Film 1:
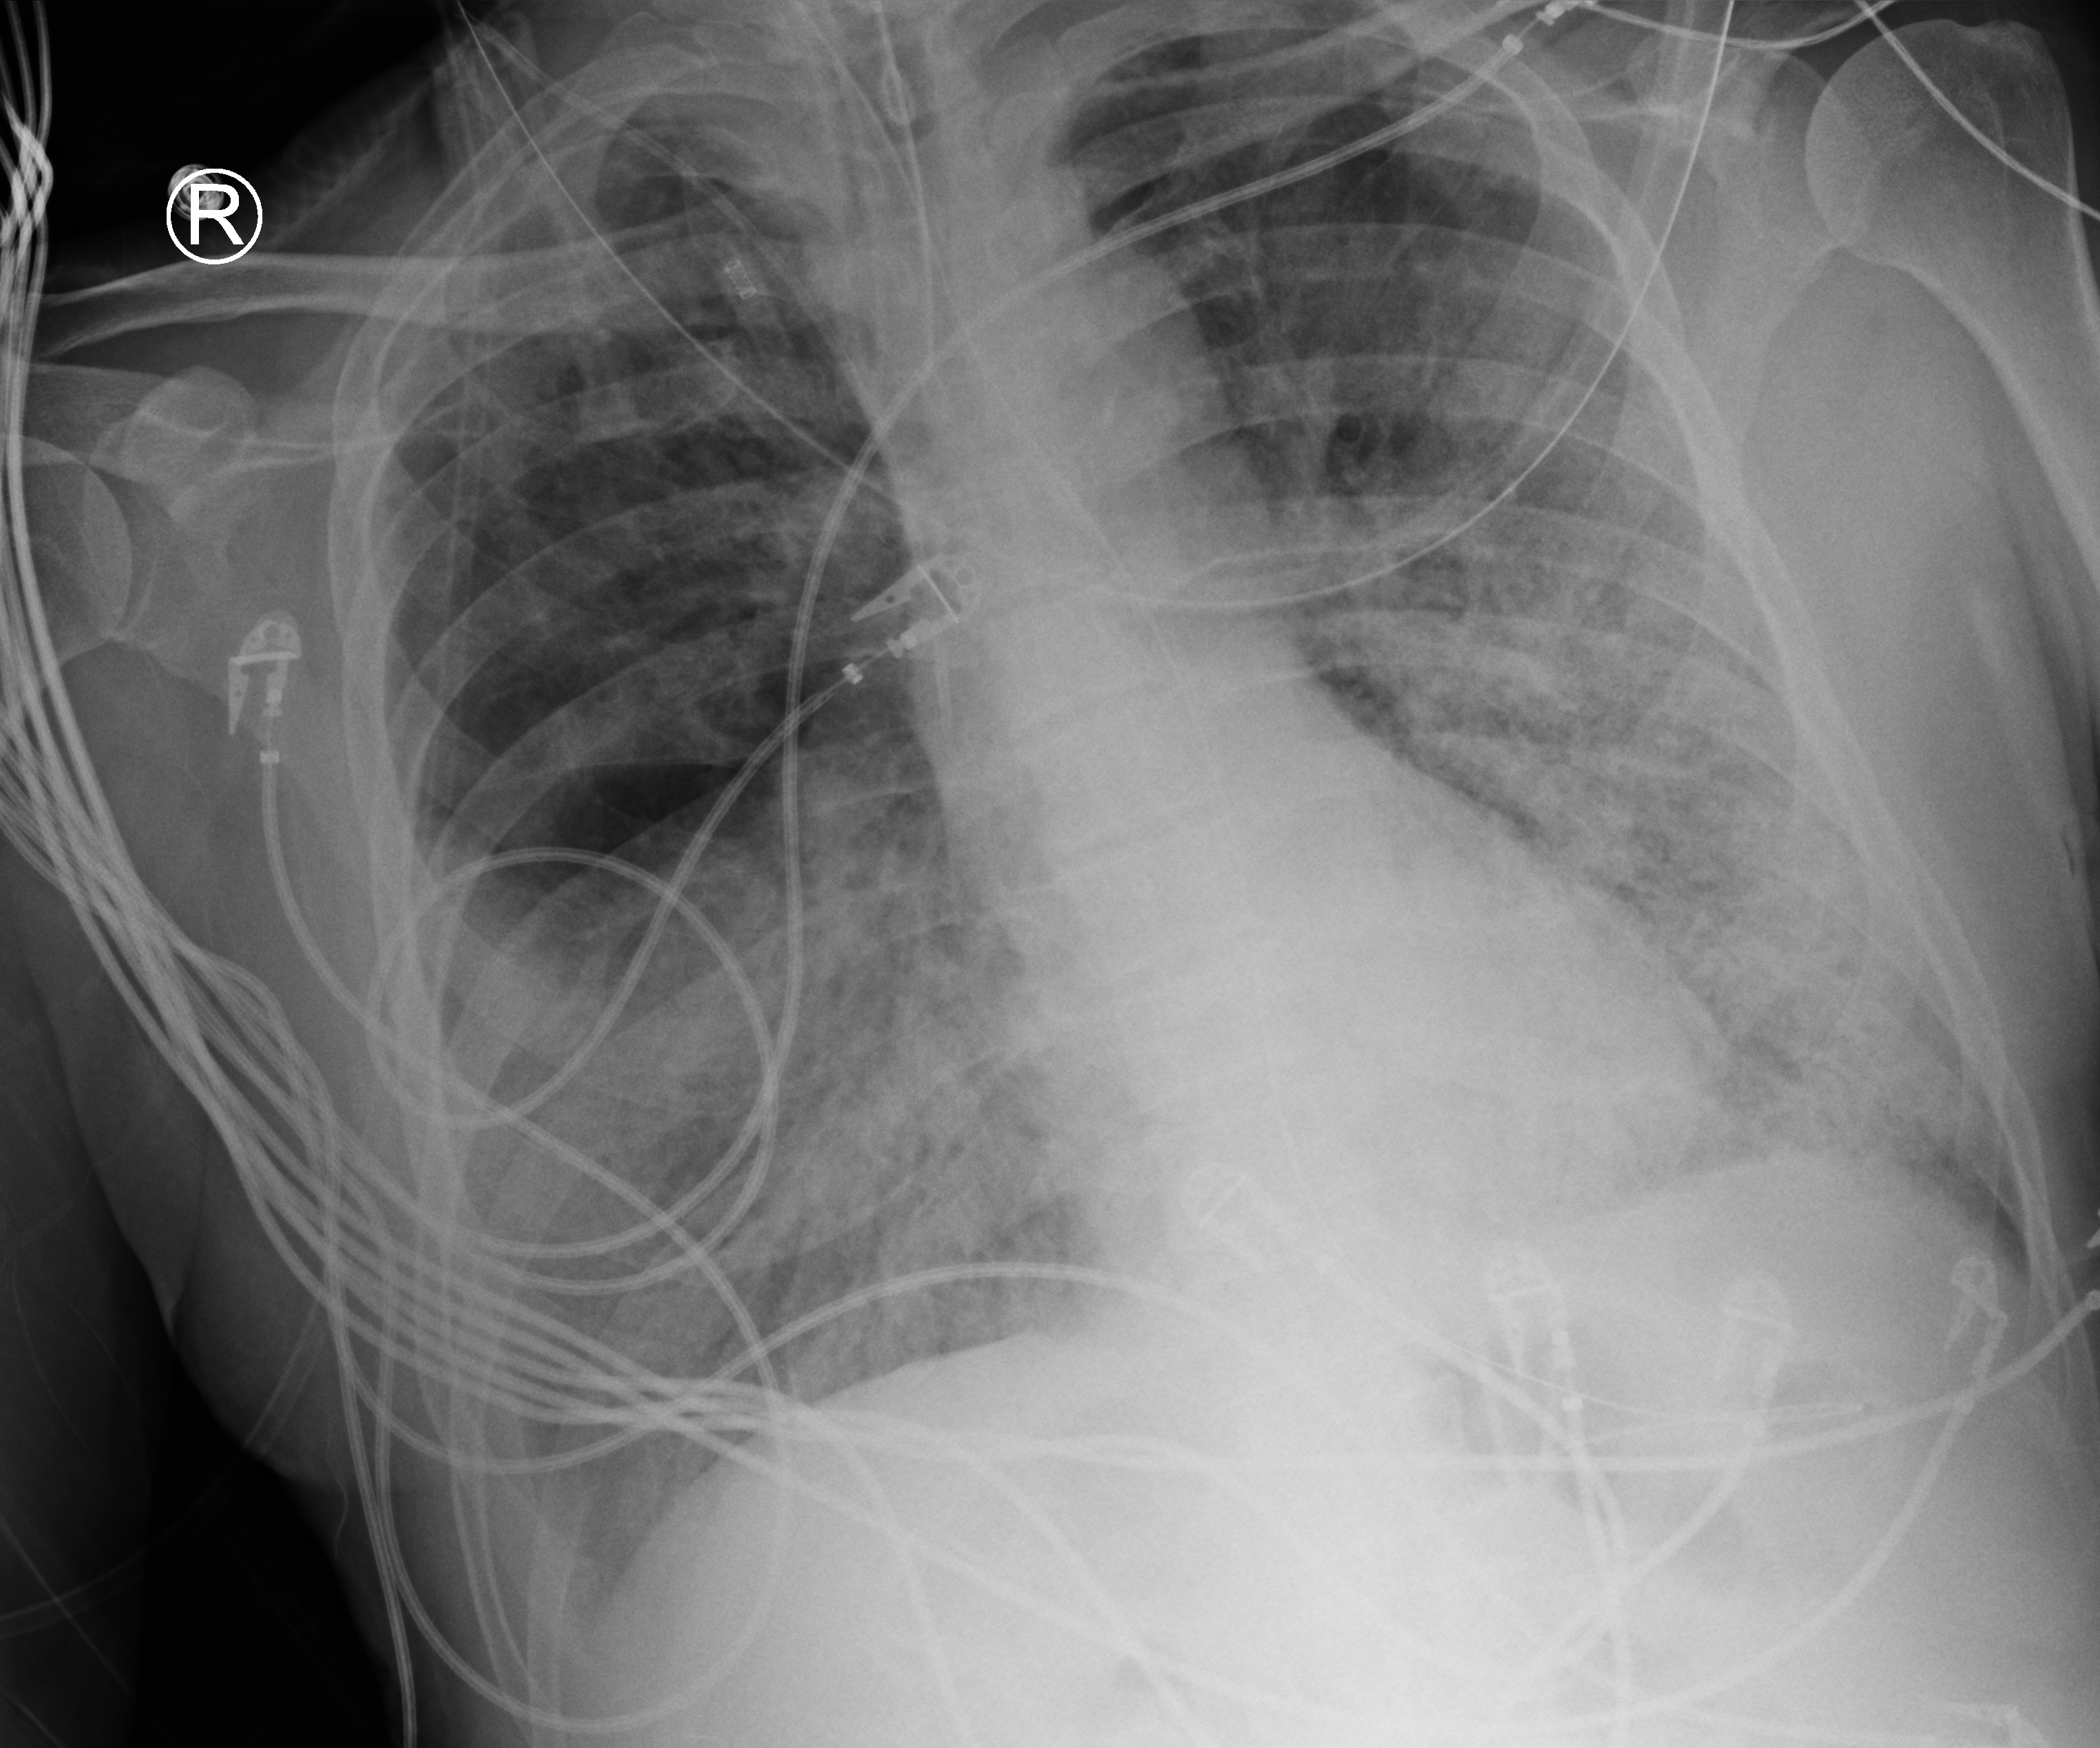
Chest X-ray, frontal view.
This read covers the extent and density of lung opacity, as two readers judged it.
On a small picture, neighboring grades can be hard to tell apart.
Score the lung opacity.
Right lung: mixed opacity, mostly consolidation, involving 51–100% (readers differ). Left lung: mixed opacity, mostly consolidation, involving 51–100% (readers differ).
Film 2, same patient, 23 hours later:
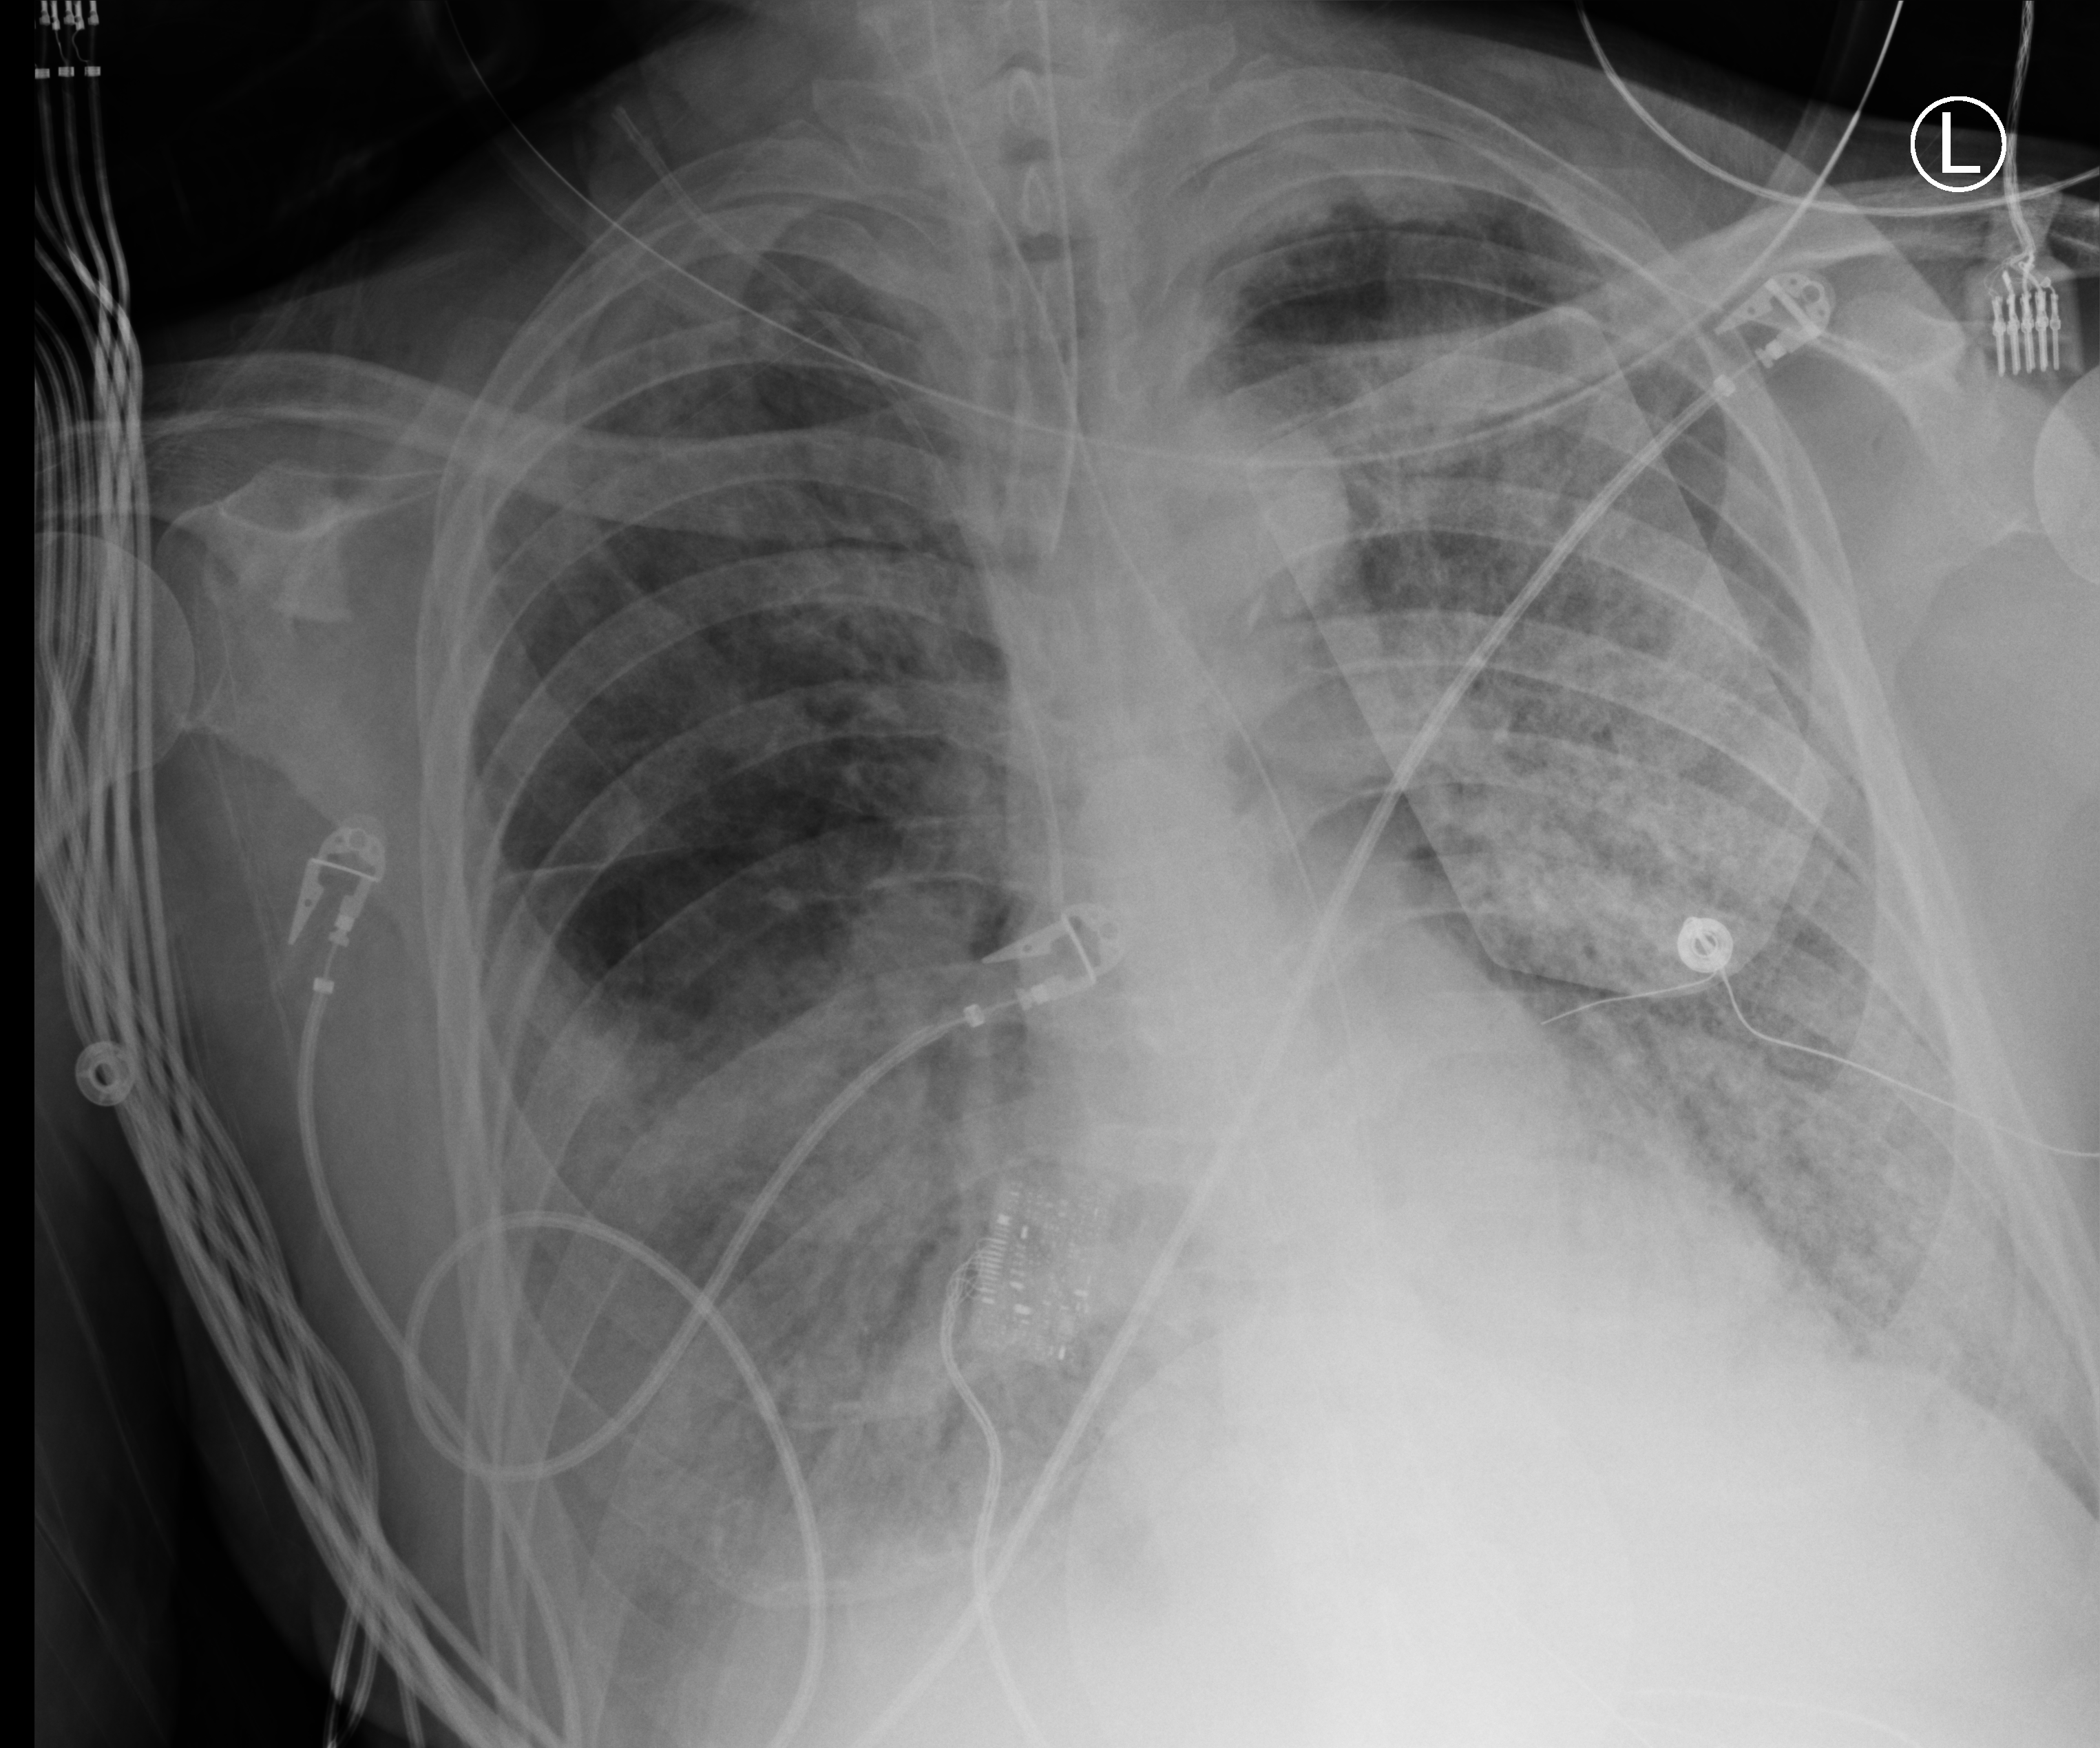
Right lung: mixed opacity, mostly consolidation, involving 51–100% (readers differ). Left lung: mixed opacity, mostly consolidation, involving 51–100% (readers differ).
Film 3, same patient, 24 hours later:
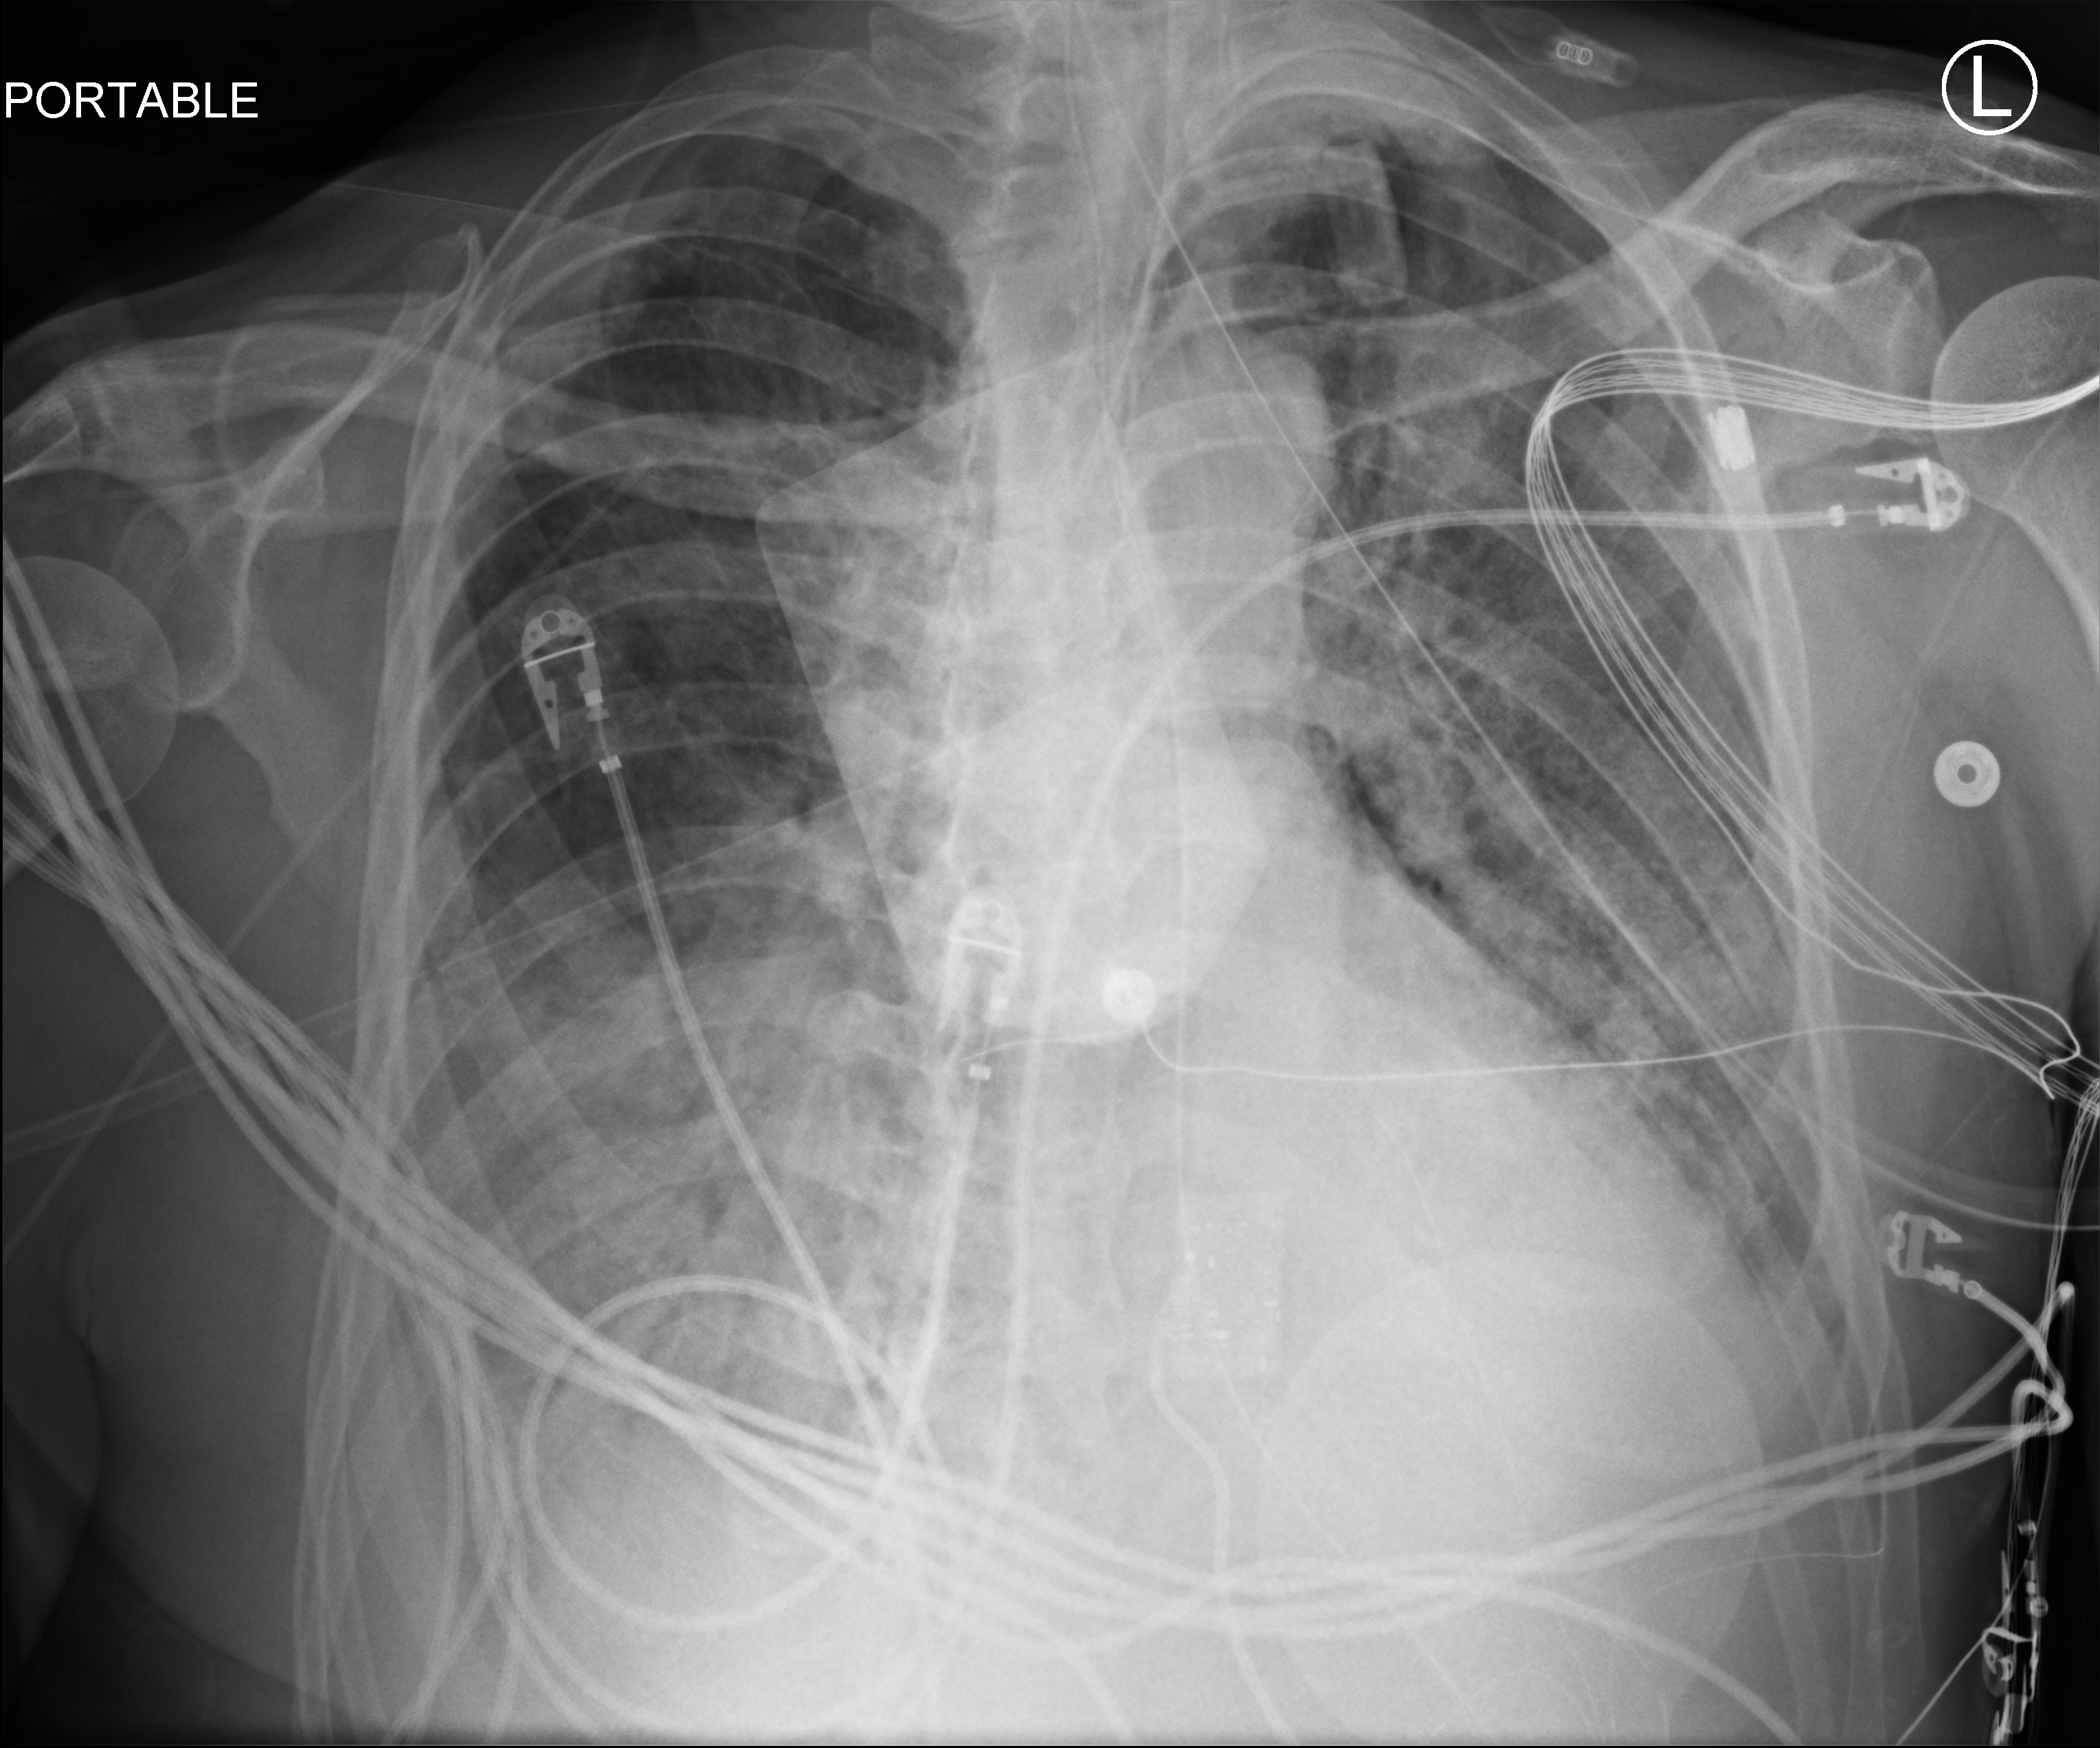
Right lung: mixed opacity, mostly ground-glass, involving 51–100% (readers differ). Left lung: mixed opacity, mostly ground-glass, involving 51–100% (readers differ).
The first and last films have the same mean total extent, 7 of 8.